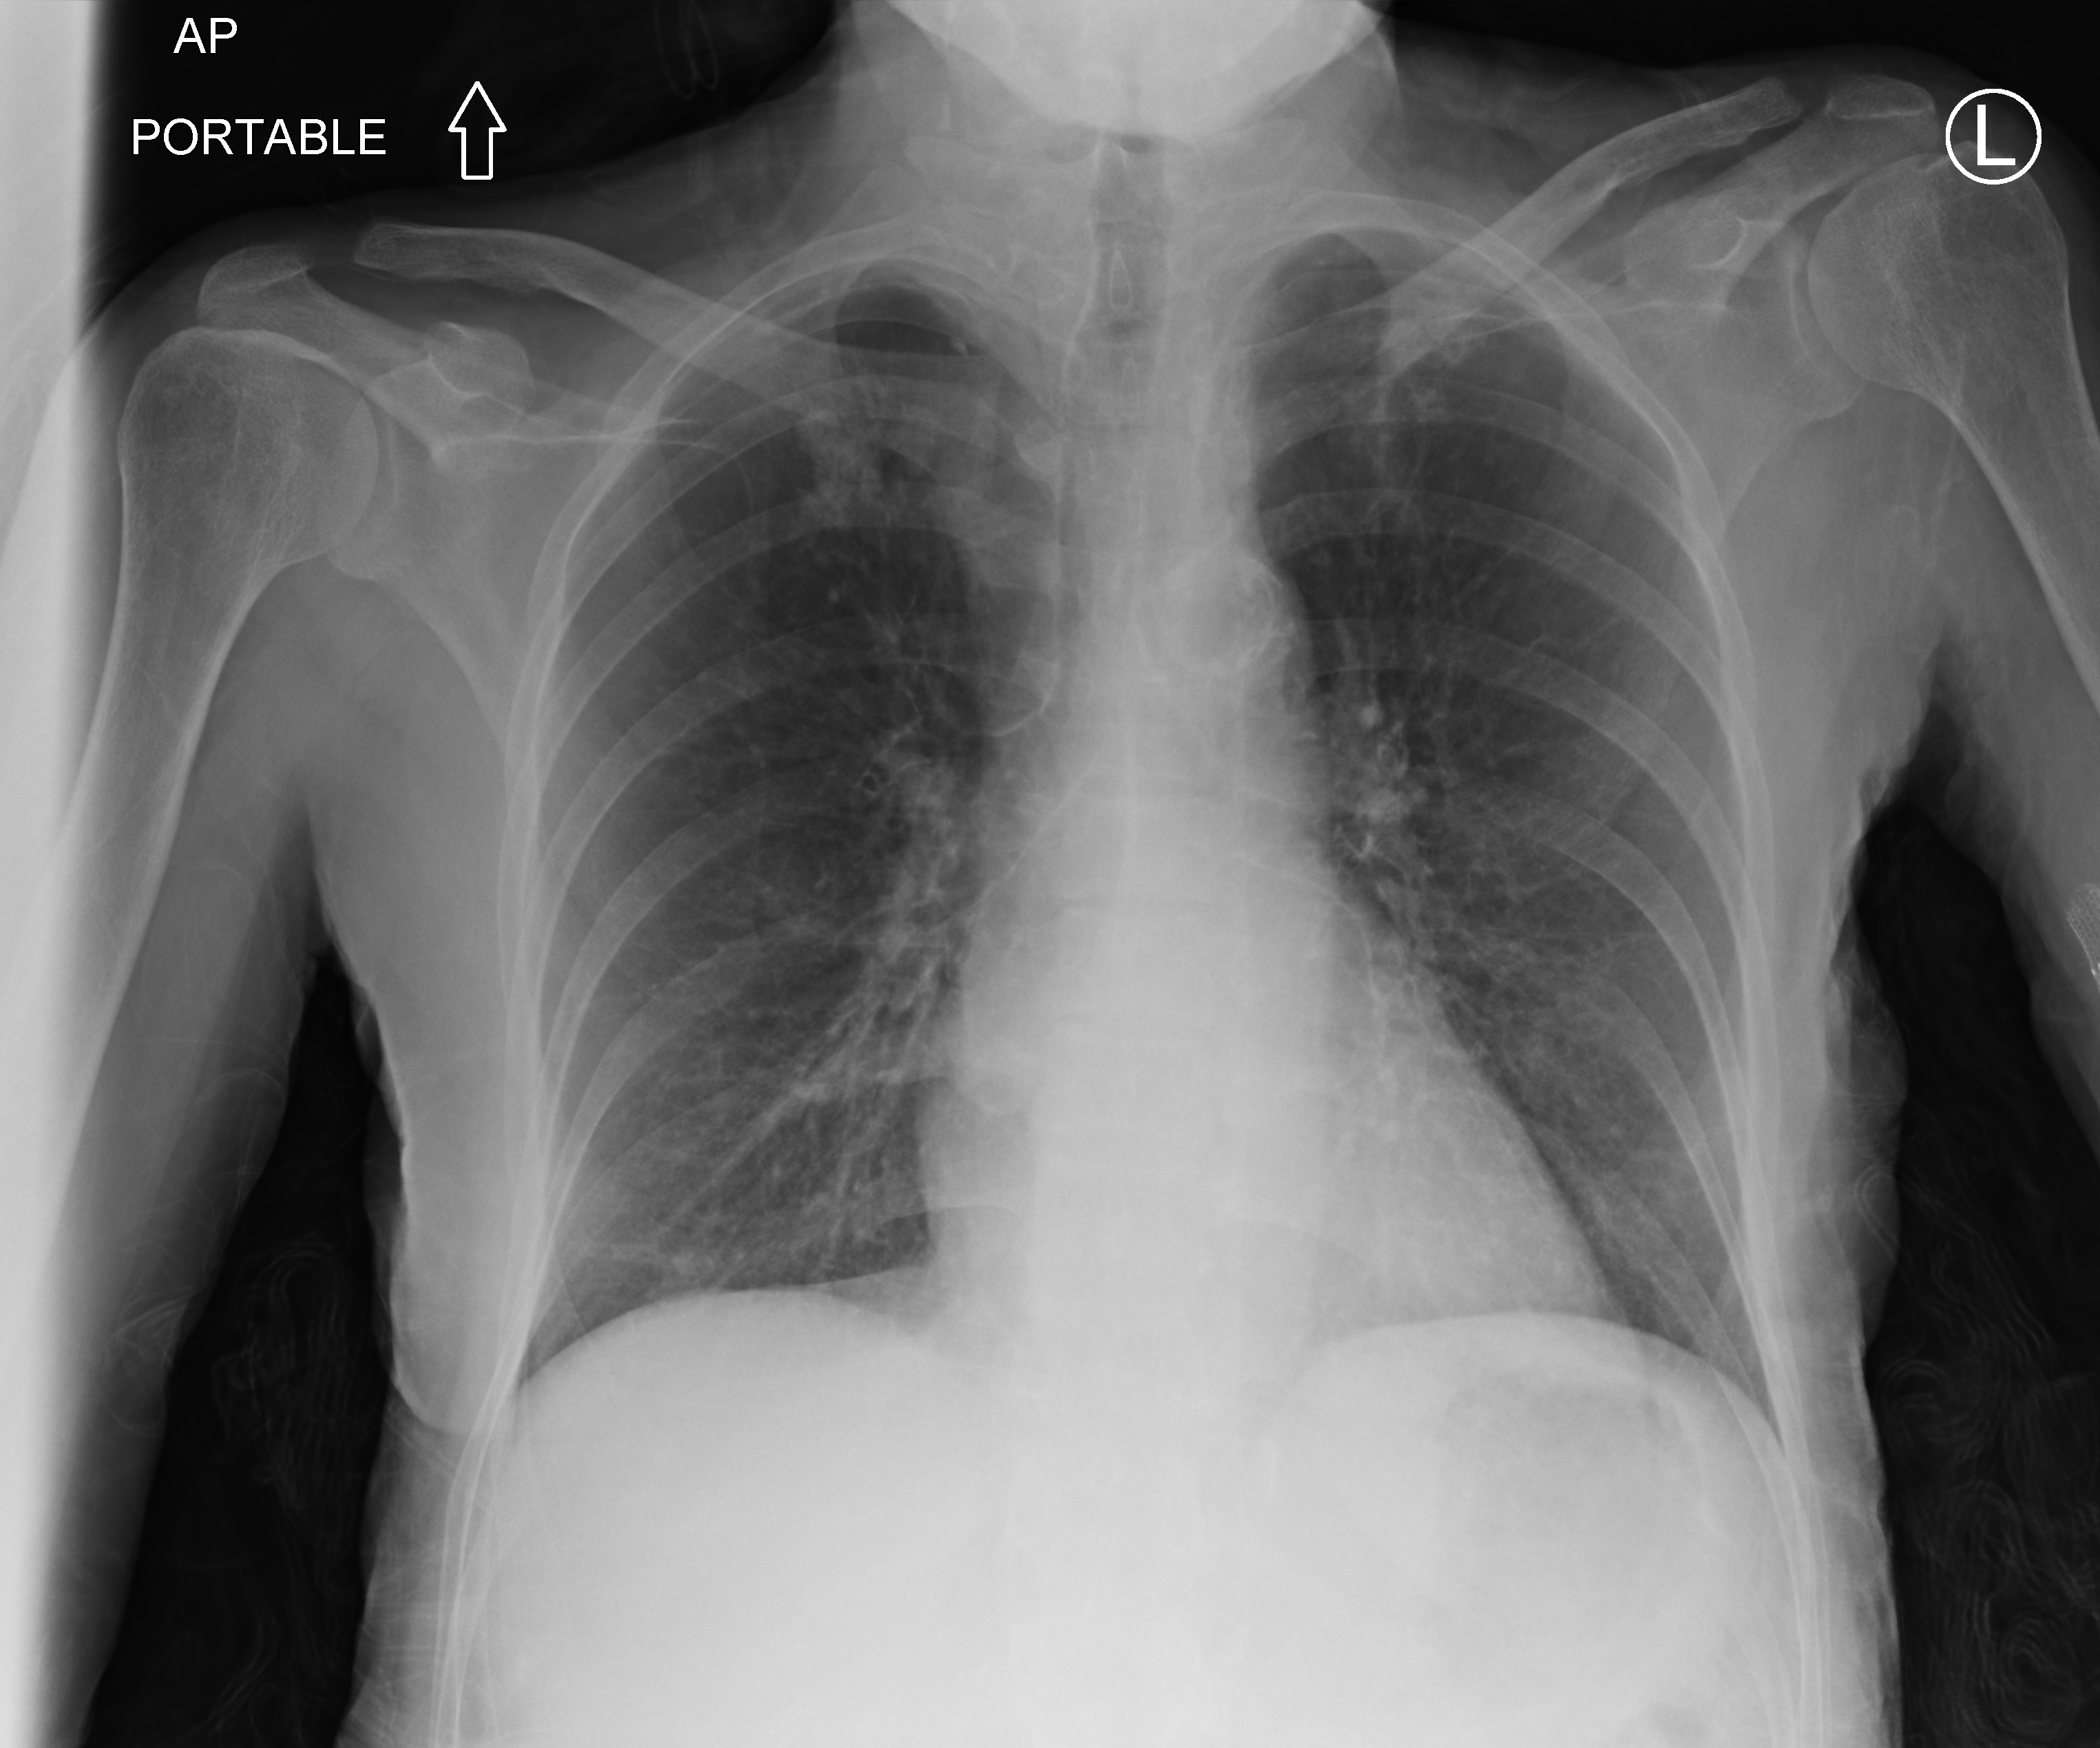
Frontal chest radiograph.
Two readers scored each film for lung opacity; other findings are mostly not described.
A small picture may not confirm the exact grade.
Right lung: one reader saw ground-glass opacity, involving under 25%; the other saw mixed opacity, mostly ground-glass, involving under 25%. Left lung: one reader saw ground-glass opacity, involving under 25%; the other saw mixed opacity, mostly ground-glass, involving under 25%.